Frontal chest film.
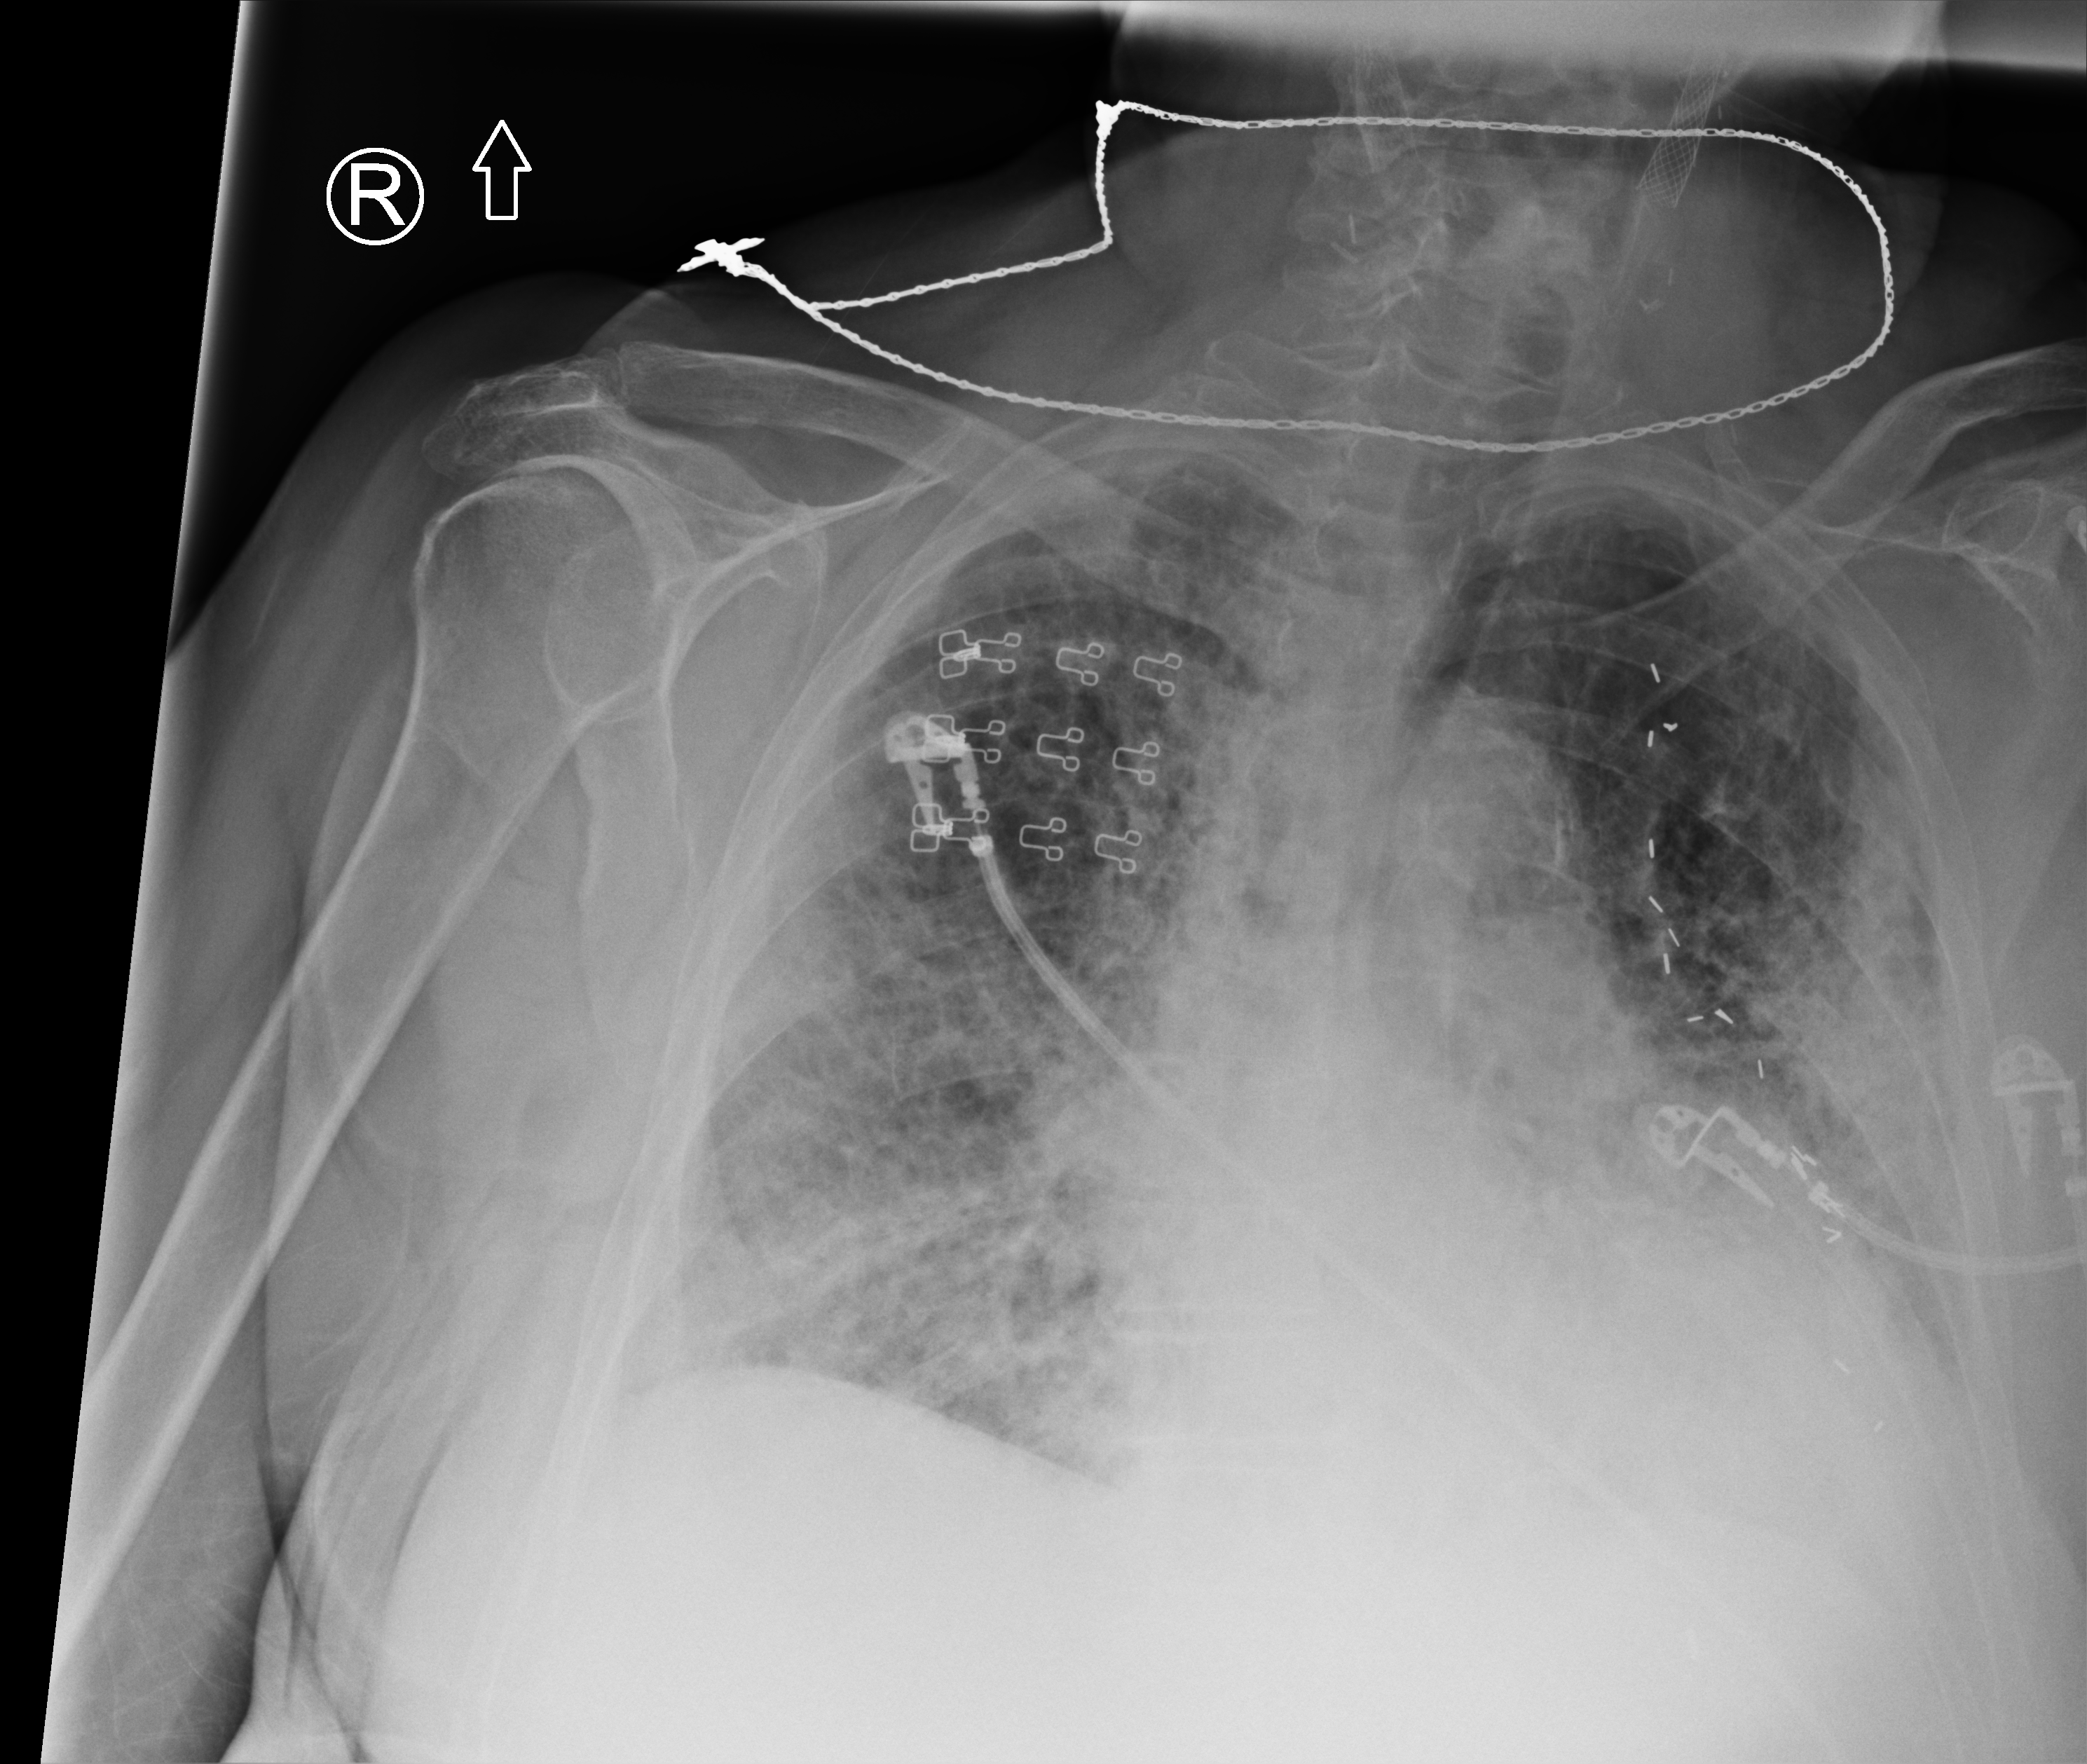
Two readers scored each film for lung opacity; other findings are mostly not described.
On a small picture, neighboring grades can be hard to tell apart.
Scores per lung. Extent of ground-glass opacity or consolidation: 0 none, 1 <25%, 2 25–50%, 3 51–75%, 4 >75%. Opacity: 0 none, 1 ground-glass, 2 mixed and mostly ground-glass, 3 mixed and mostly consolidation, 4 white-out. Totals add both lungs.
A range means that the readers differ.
Right lung extent 4, opacity 2; left lung extent 3, opacity 3. Mean totals: extent 7 of 8, opacity 5 of 8.